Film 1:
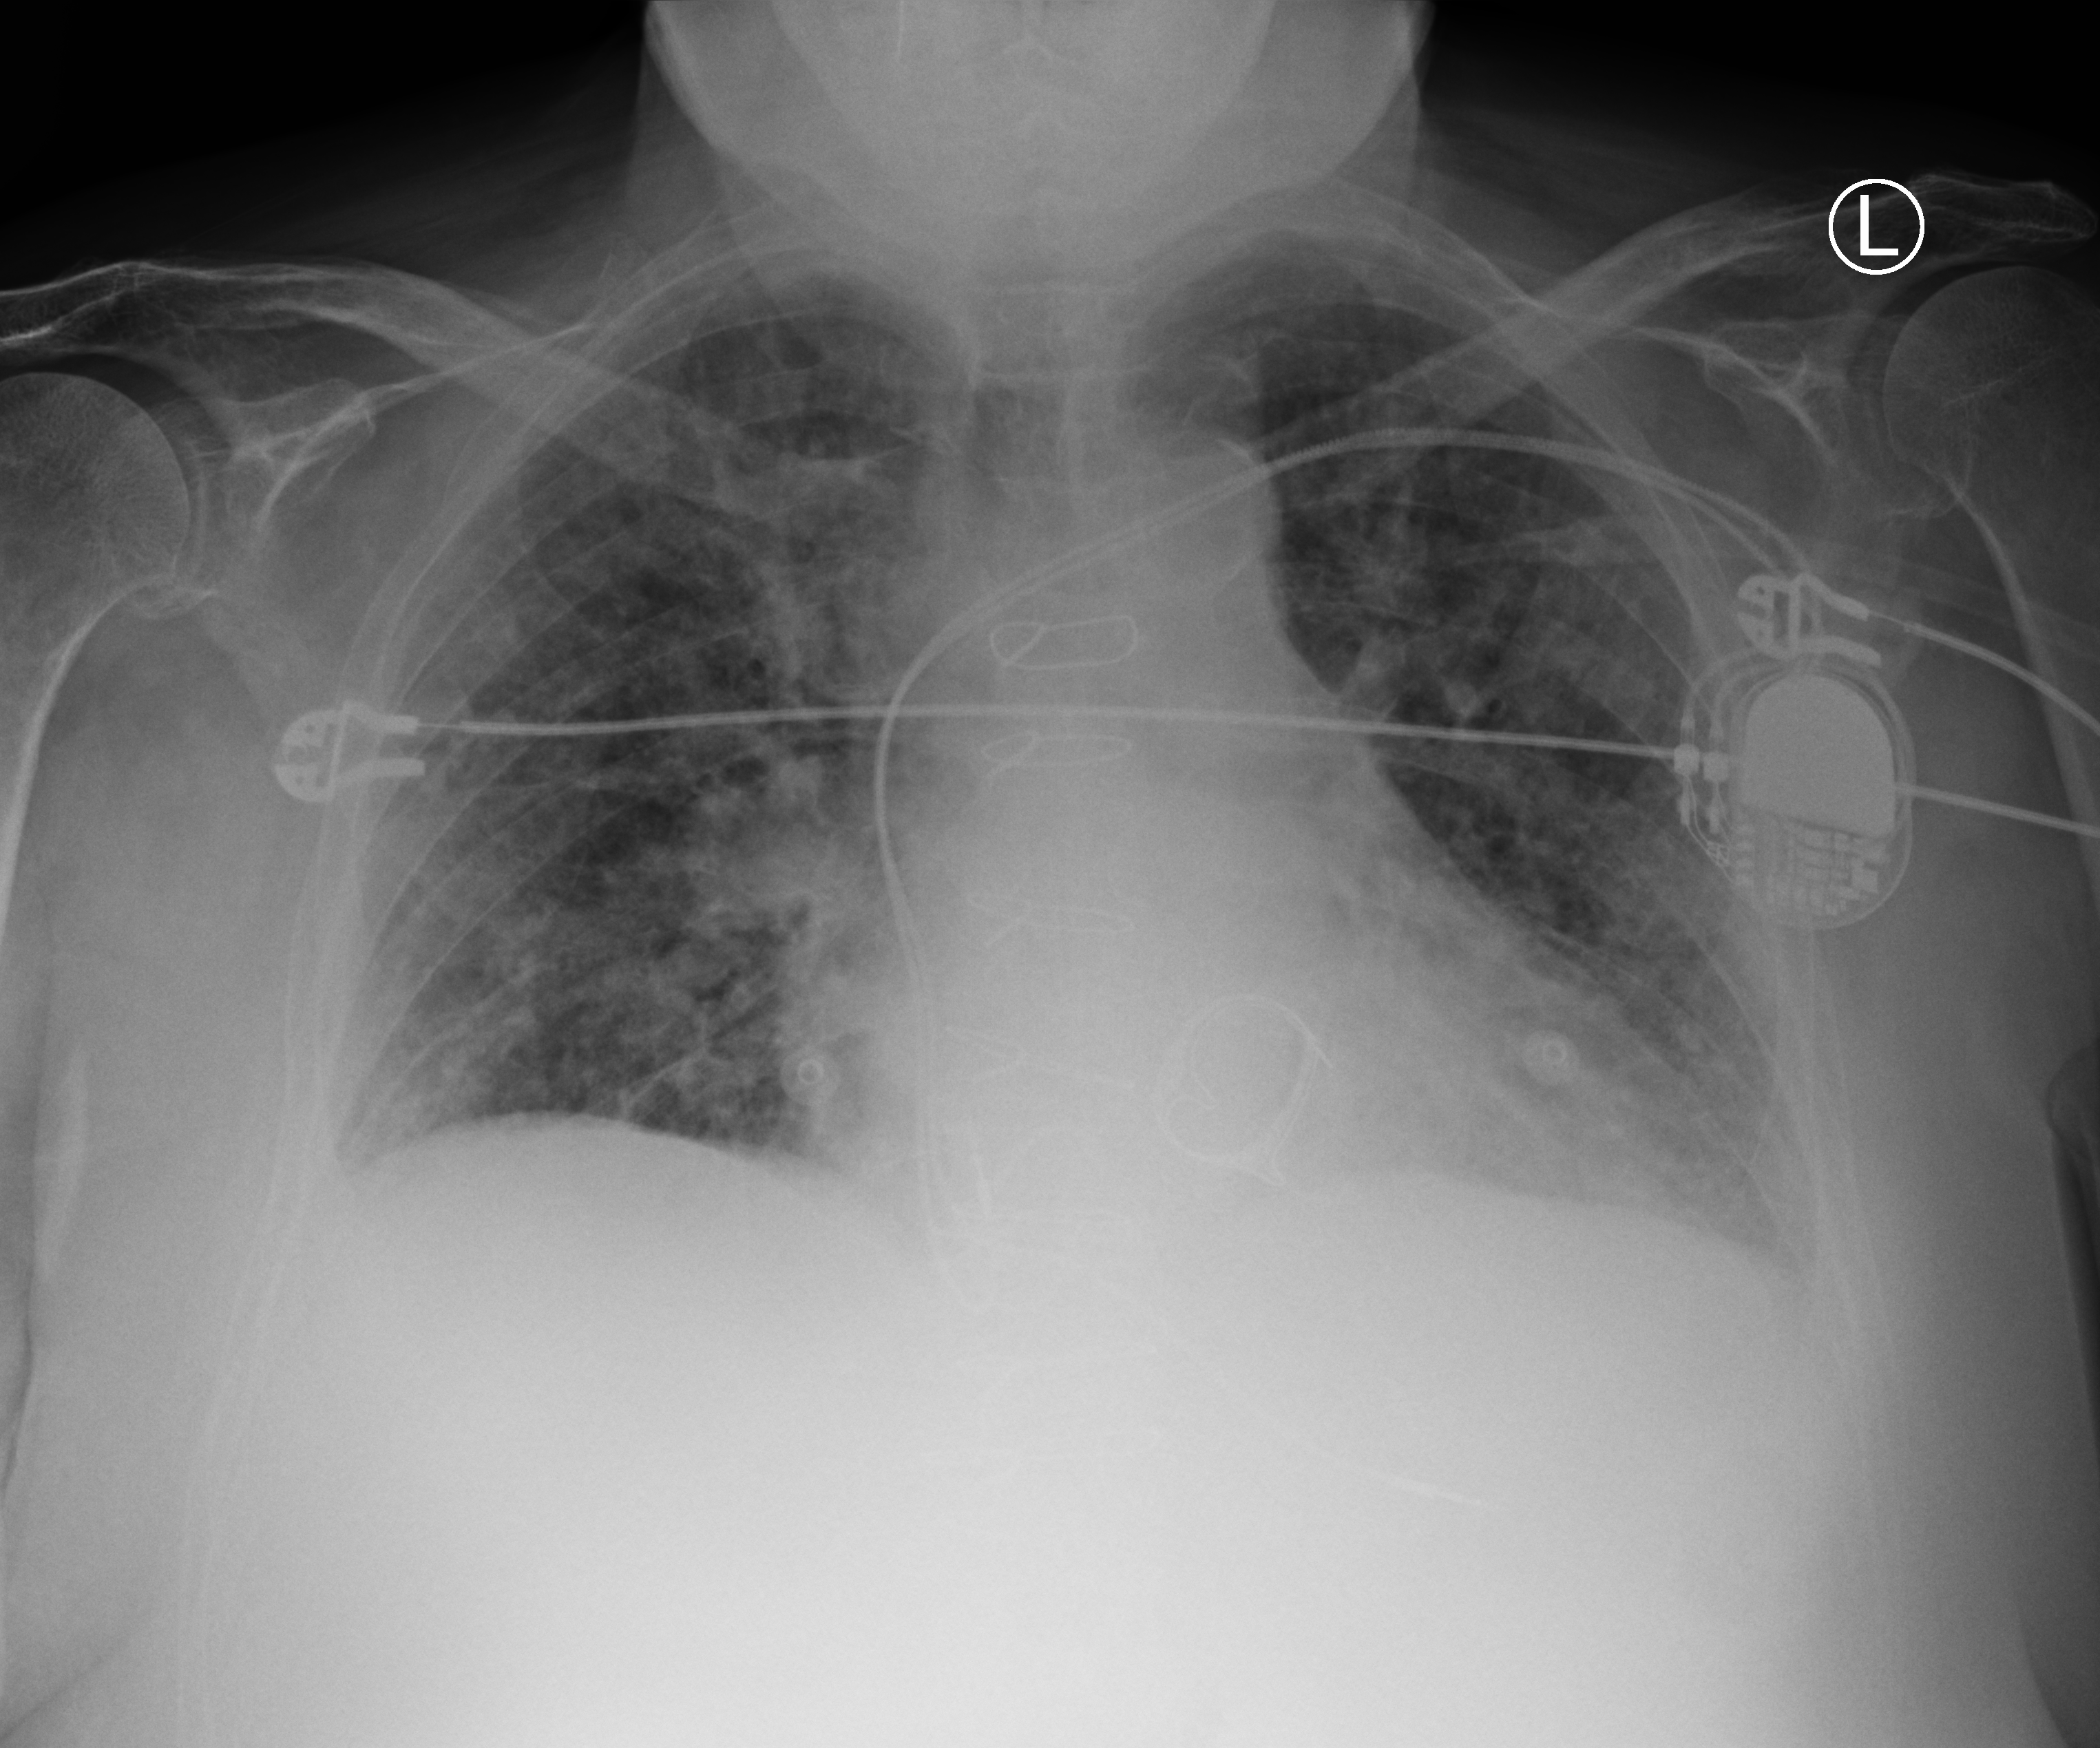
Frontal chest film.
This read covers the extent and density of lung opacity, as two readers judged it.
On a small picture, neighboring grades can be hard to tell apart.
Right lung: one reader saw ground-glass opacity, involving 25–50%; the other saw mixed opacity, mostly ground-glass, involving 51–75%. Left lung: one reader saw ground-glass opacity, involving 25–50%; the other saw mixed opacity, mostly ground-glass, involving 51–75%.
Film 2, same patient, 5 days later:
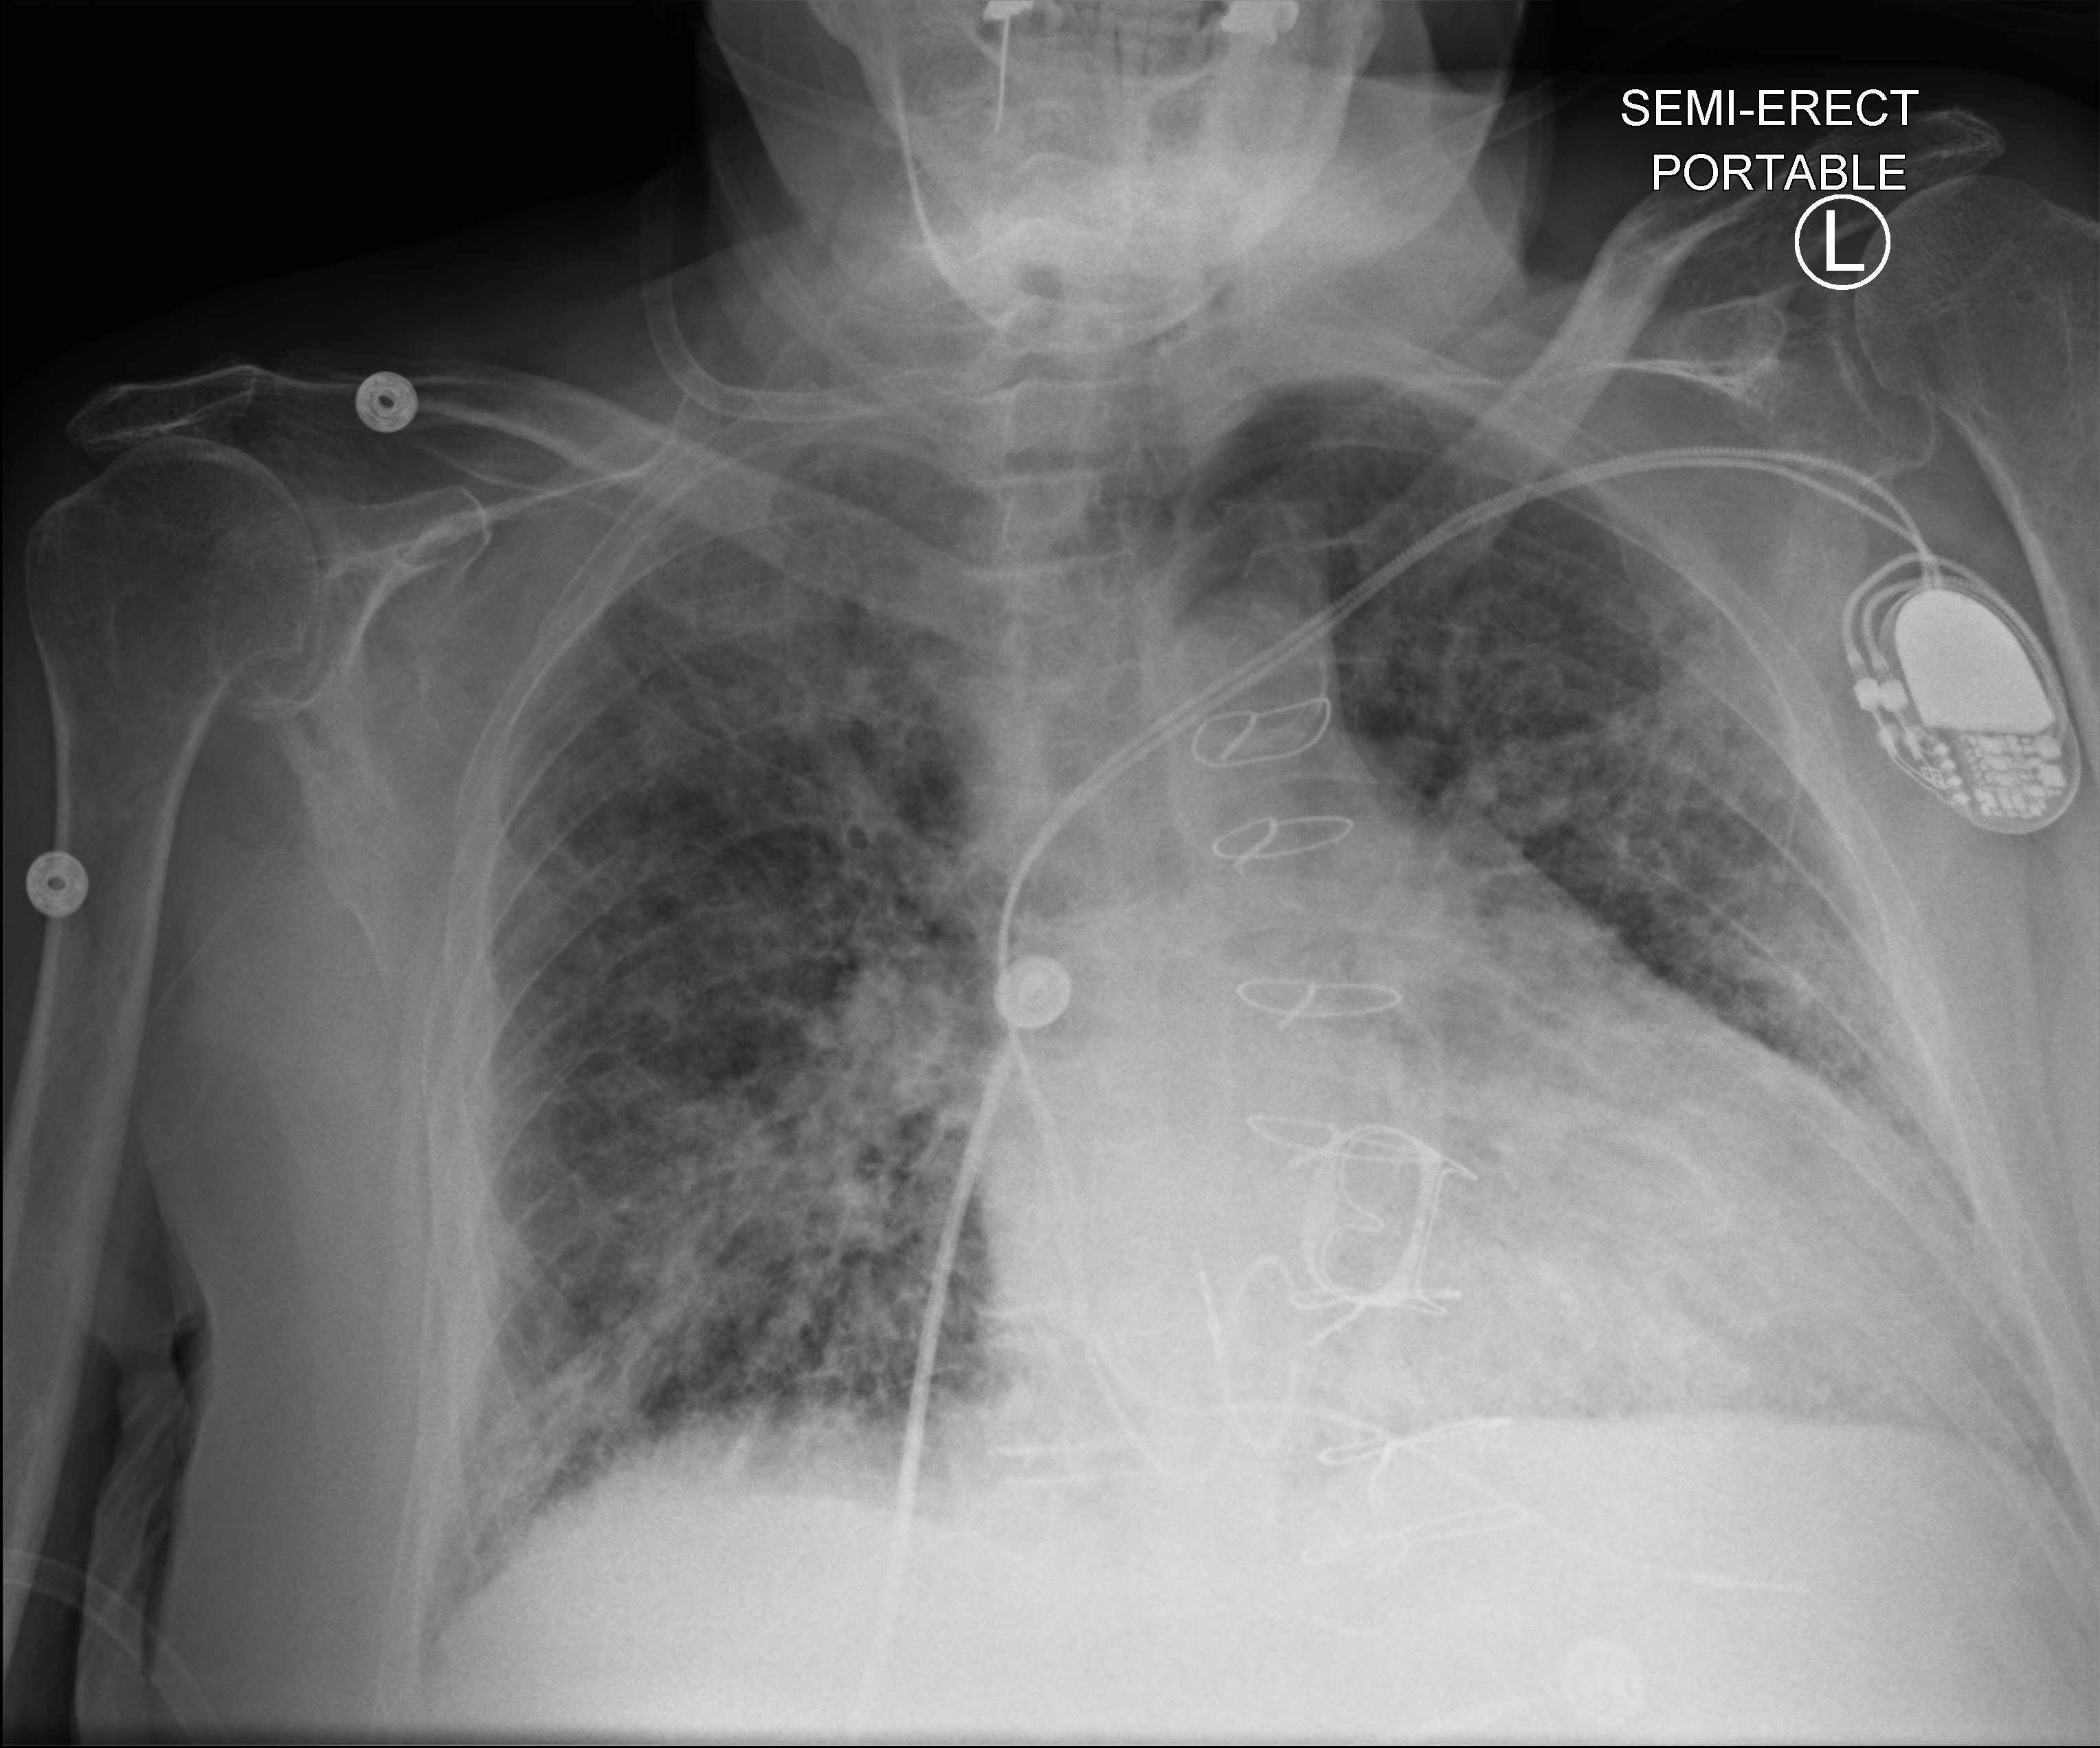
Right lung: mixed opacity, mostly ground-glass, involving 51–75%. Left lung: mixed opacity, mostly ground-glass, involving 51–75%.
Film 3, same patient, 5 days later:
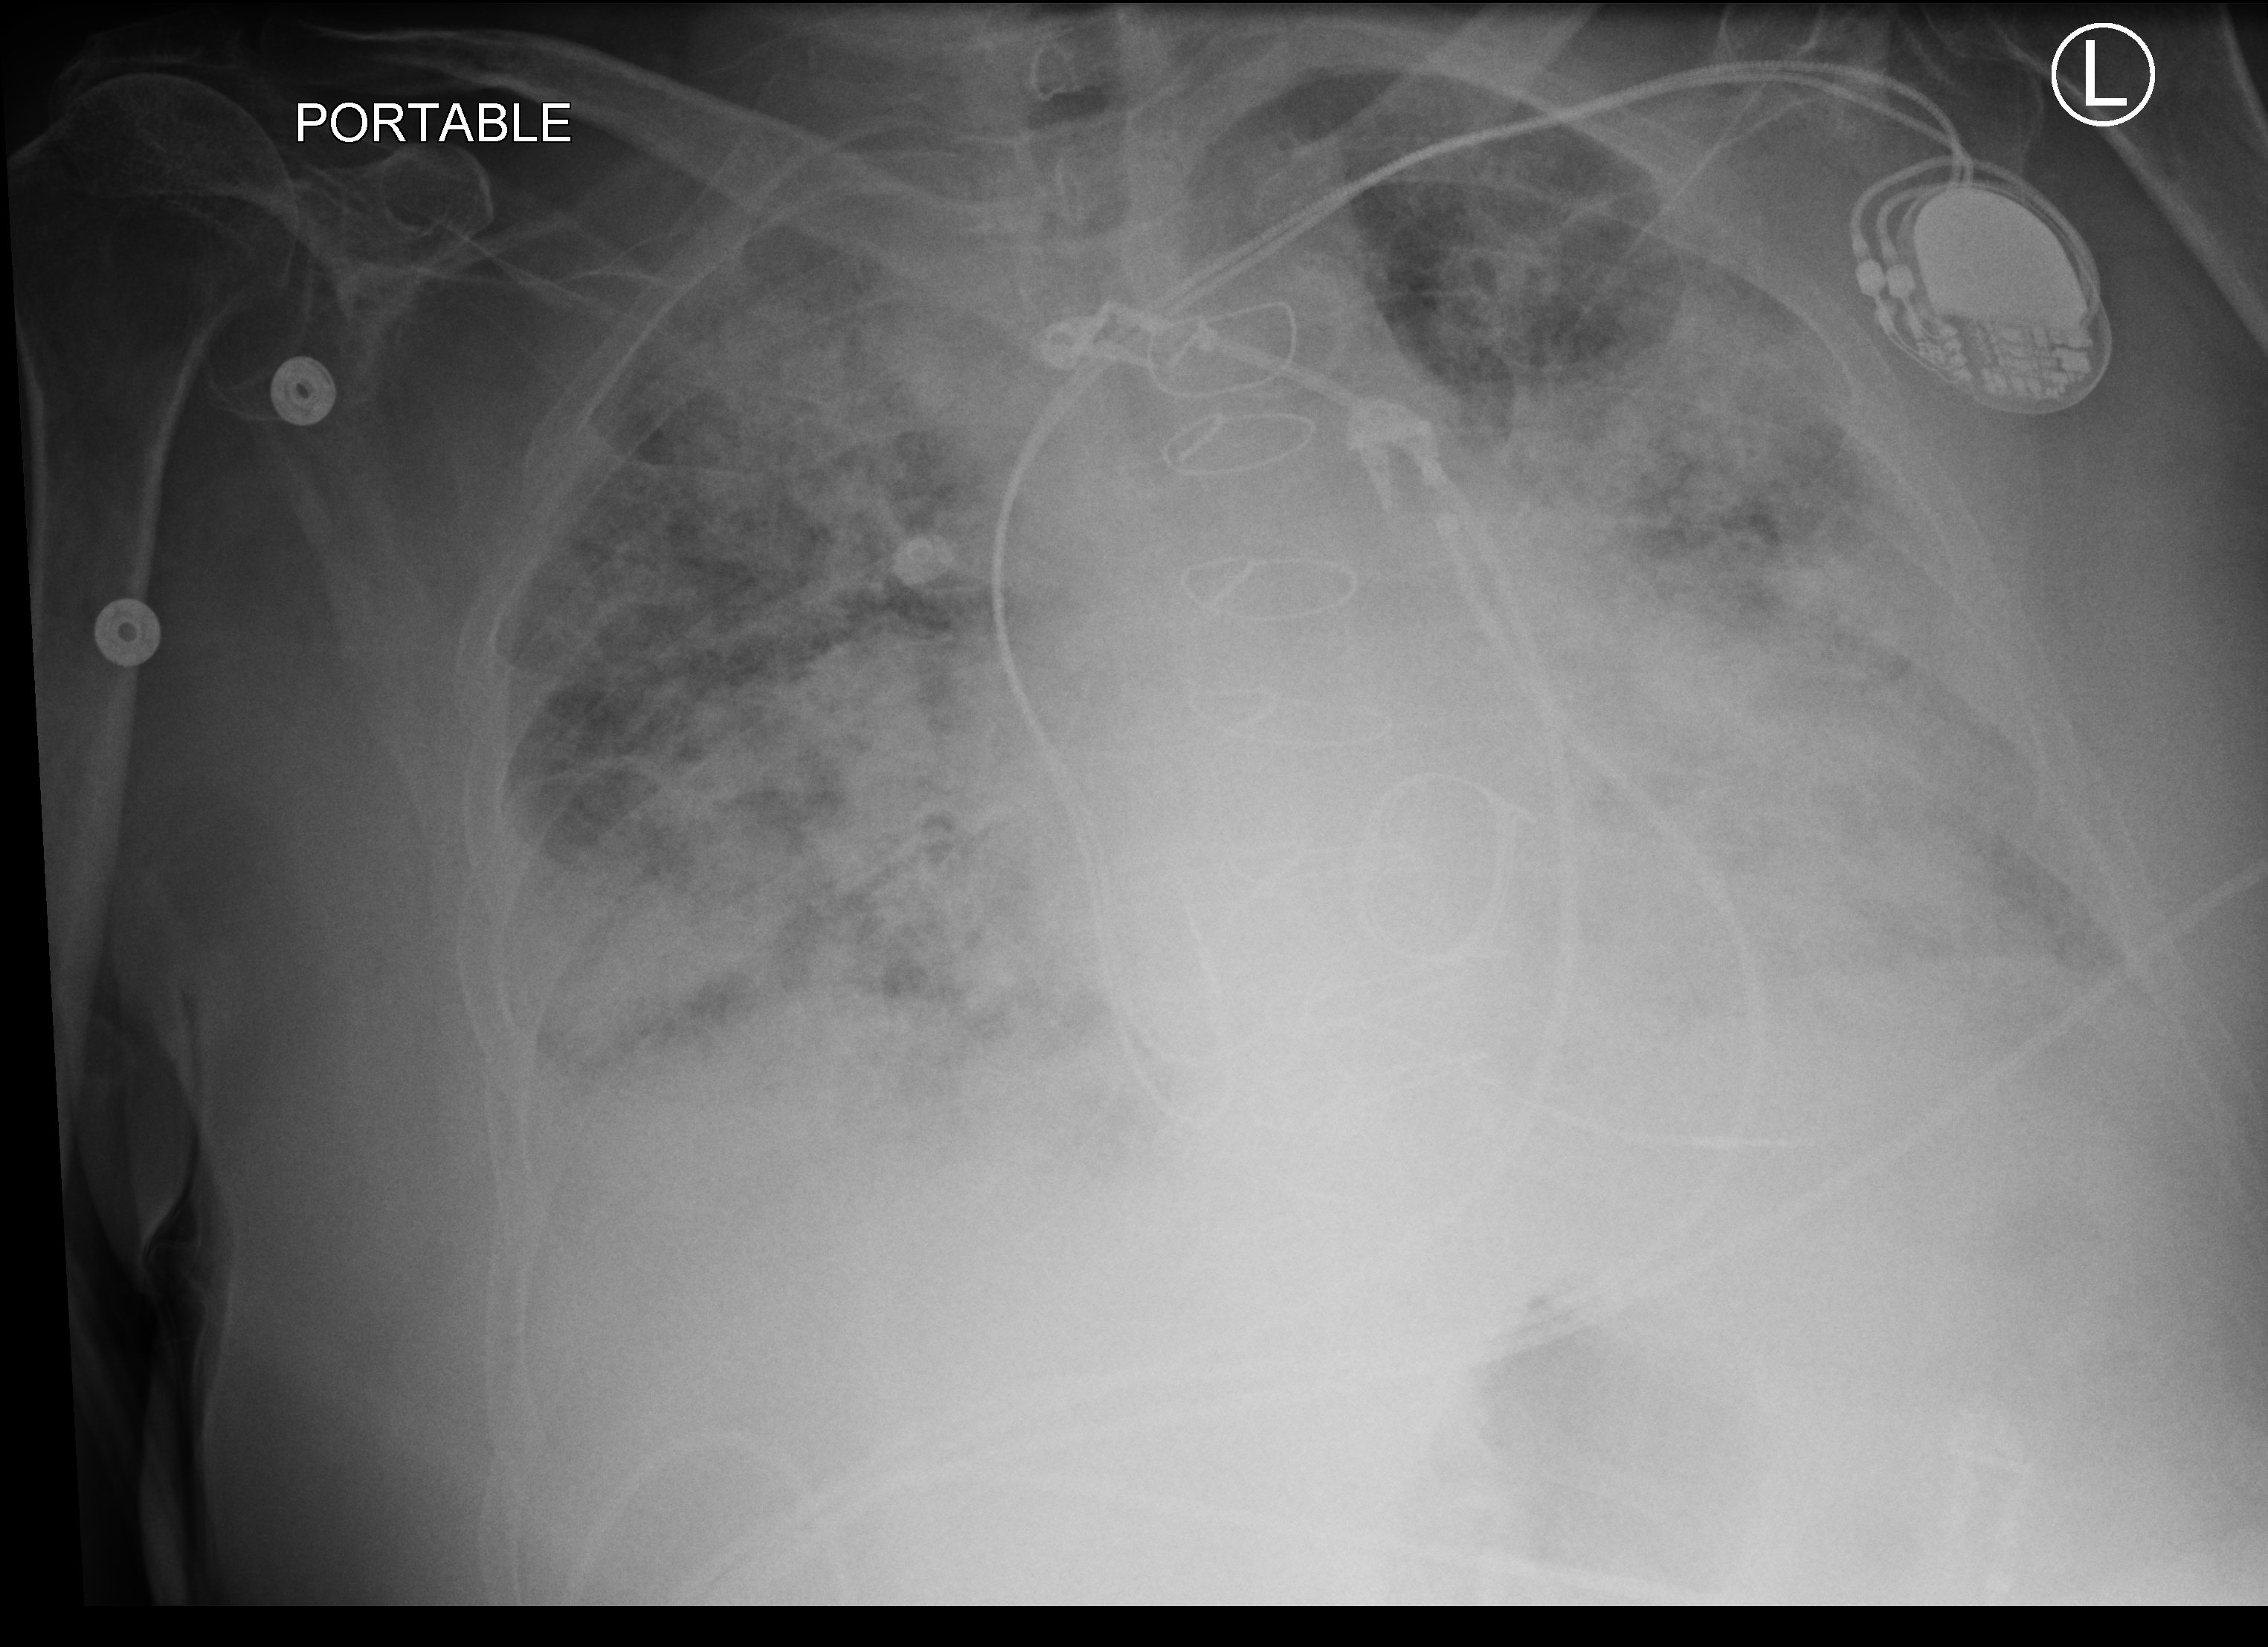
Right lung: mixed opacity, mostly consolidation, involving over 75%. Left lung: mixed opacity, mostly consolidation, involving over 75%.
From the first film to the last, mean total extent rose from 5 to 8 of 8.